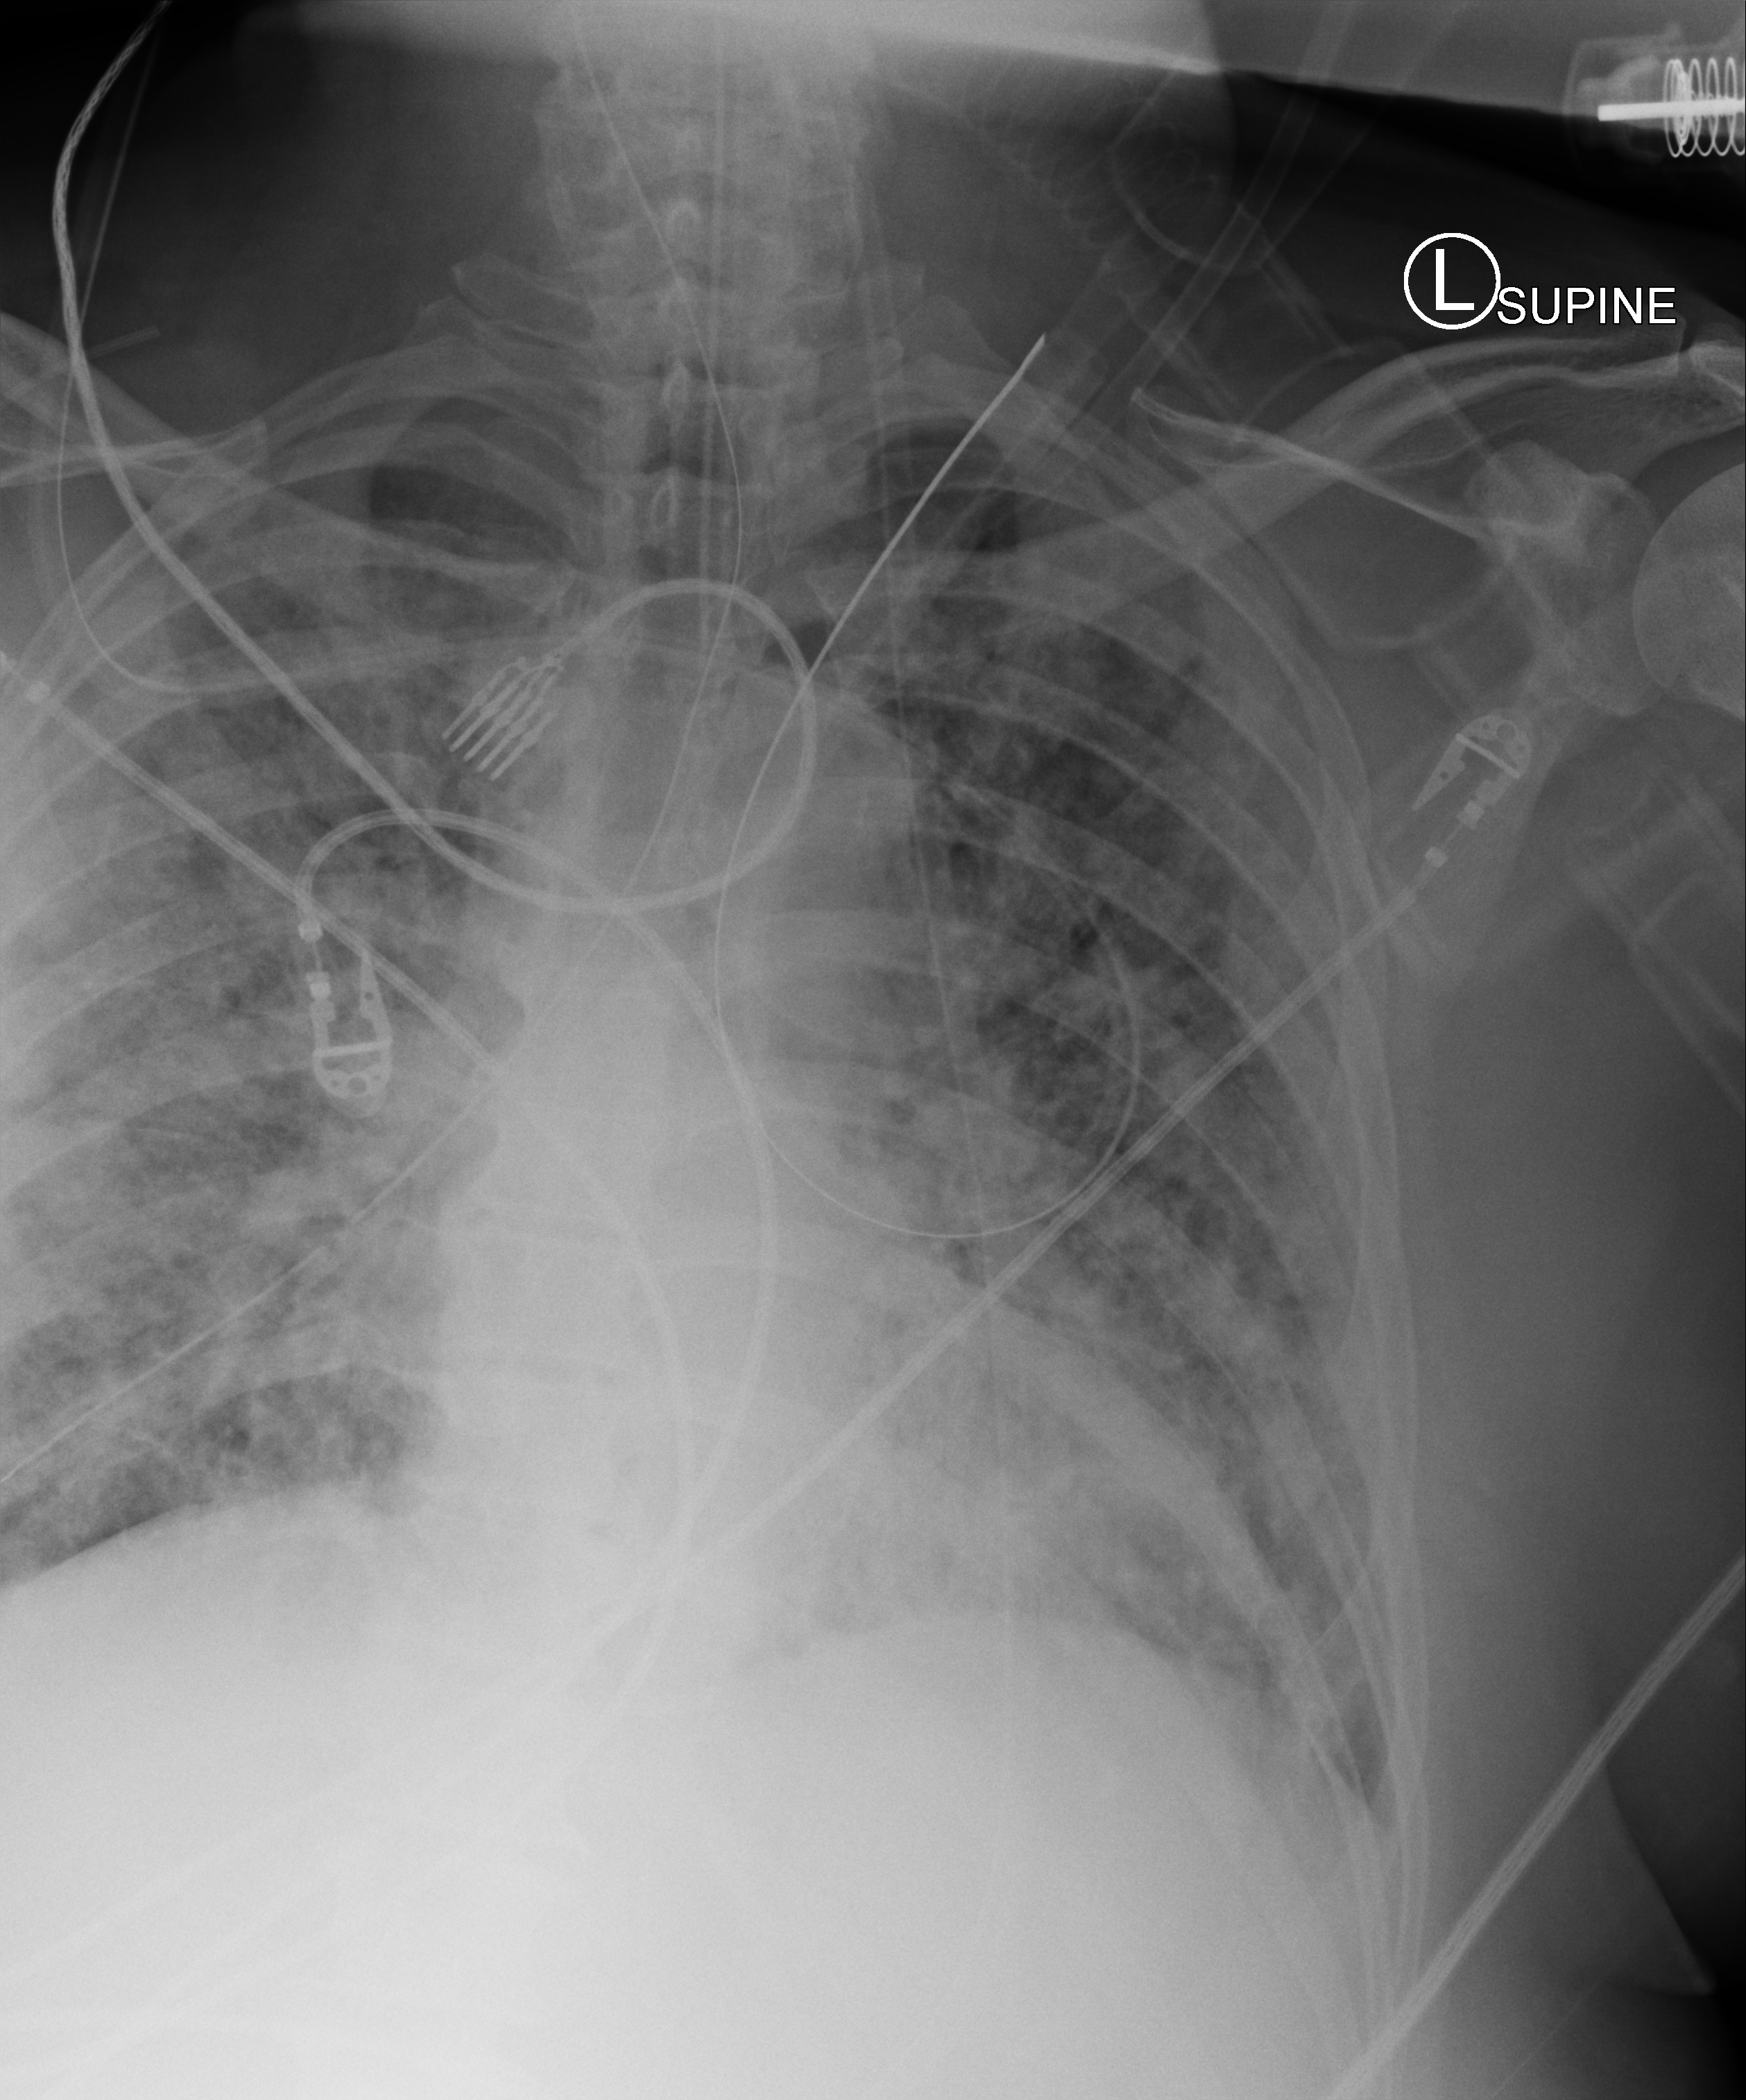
Frontal chest radiograph.
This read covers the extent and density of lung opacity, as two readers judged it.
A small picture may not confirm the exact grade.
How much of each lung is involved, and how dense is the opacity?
Right lung: mixed opacity, mostly consolidation, involving over 75%. Left lung: one reader saw mixed opacity, mostly ground-glass, involving over 75%; the other saw mixed opacity, mostly consolidation, involving over 75%.